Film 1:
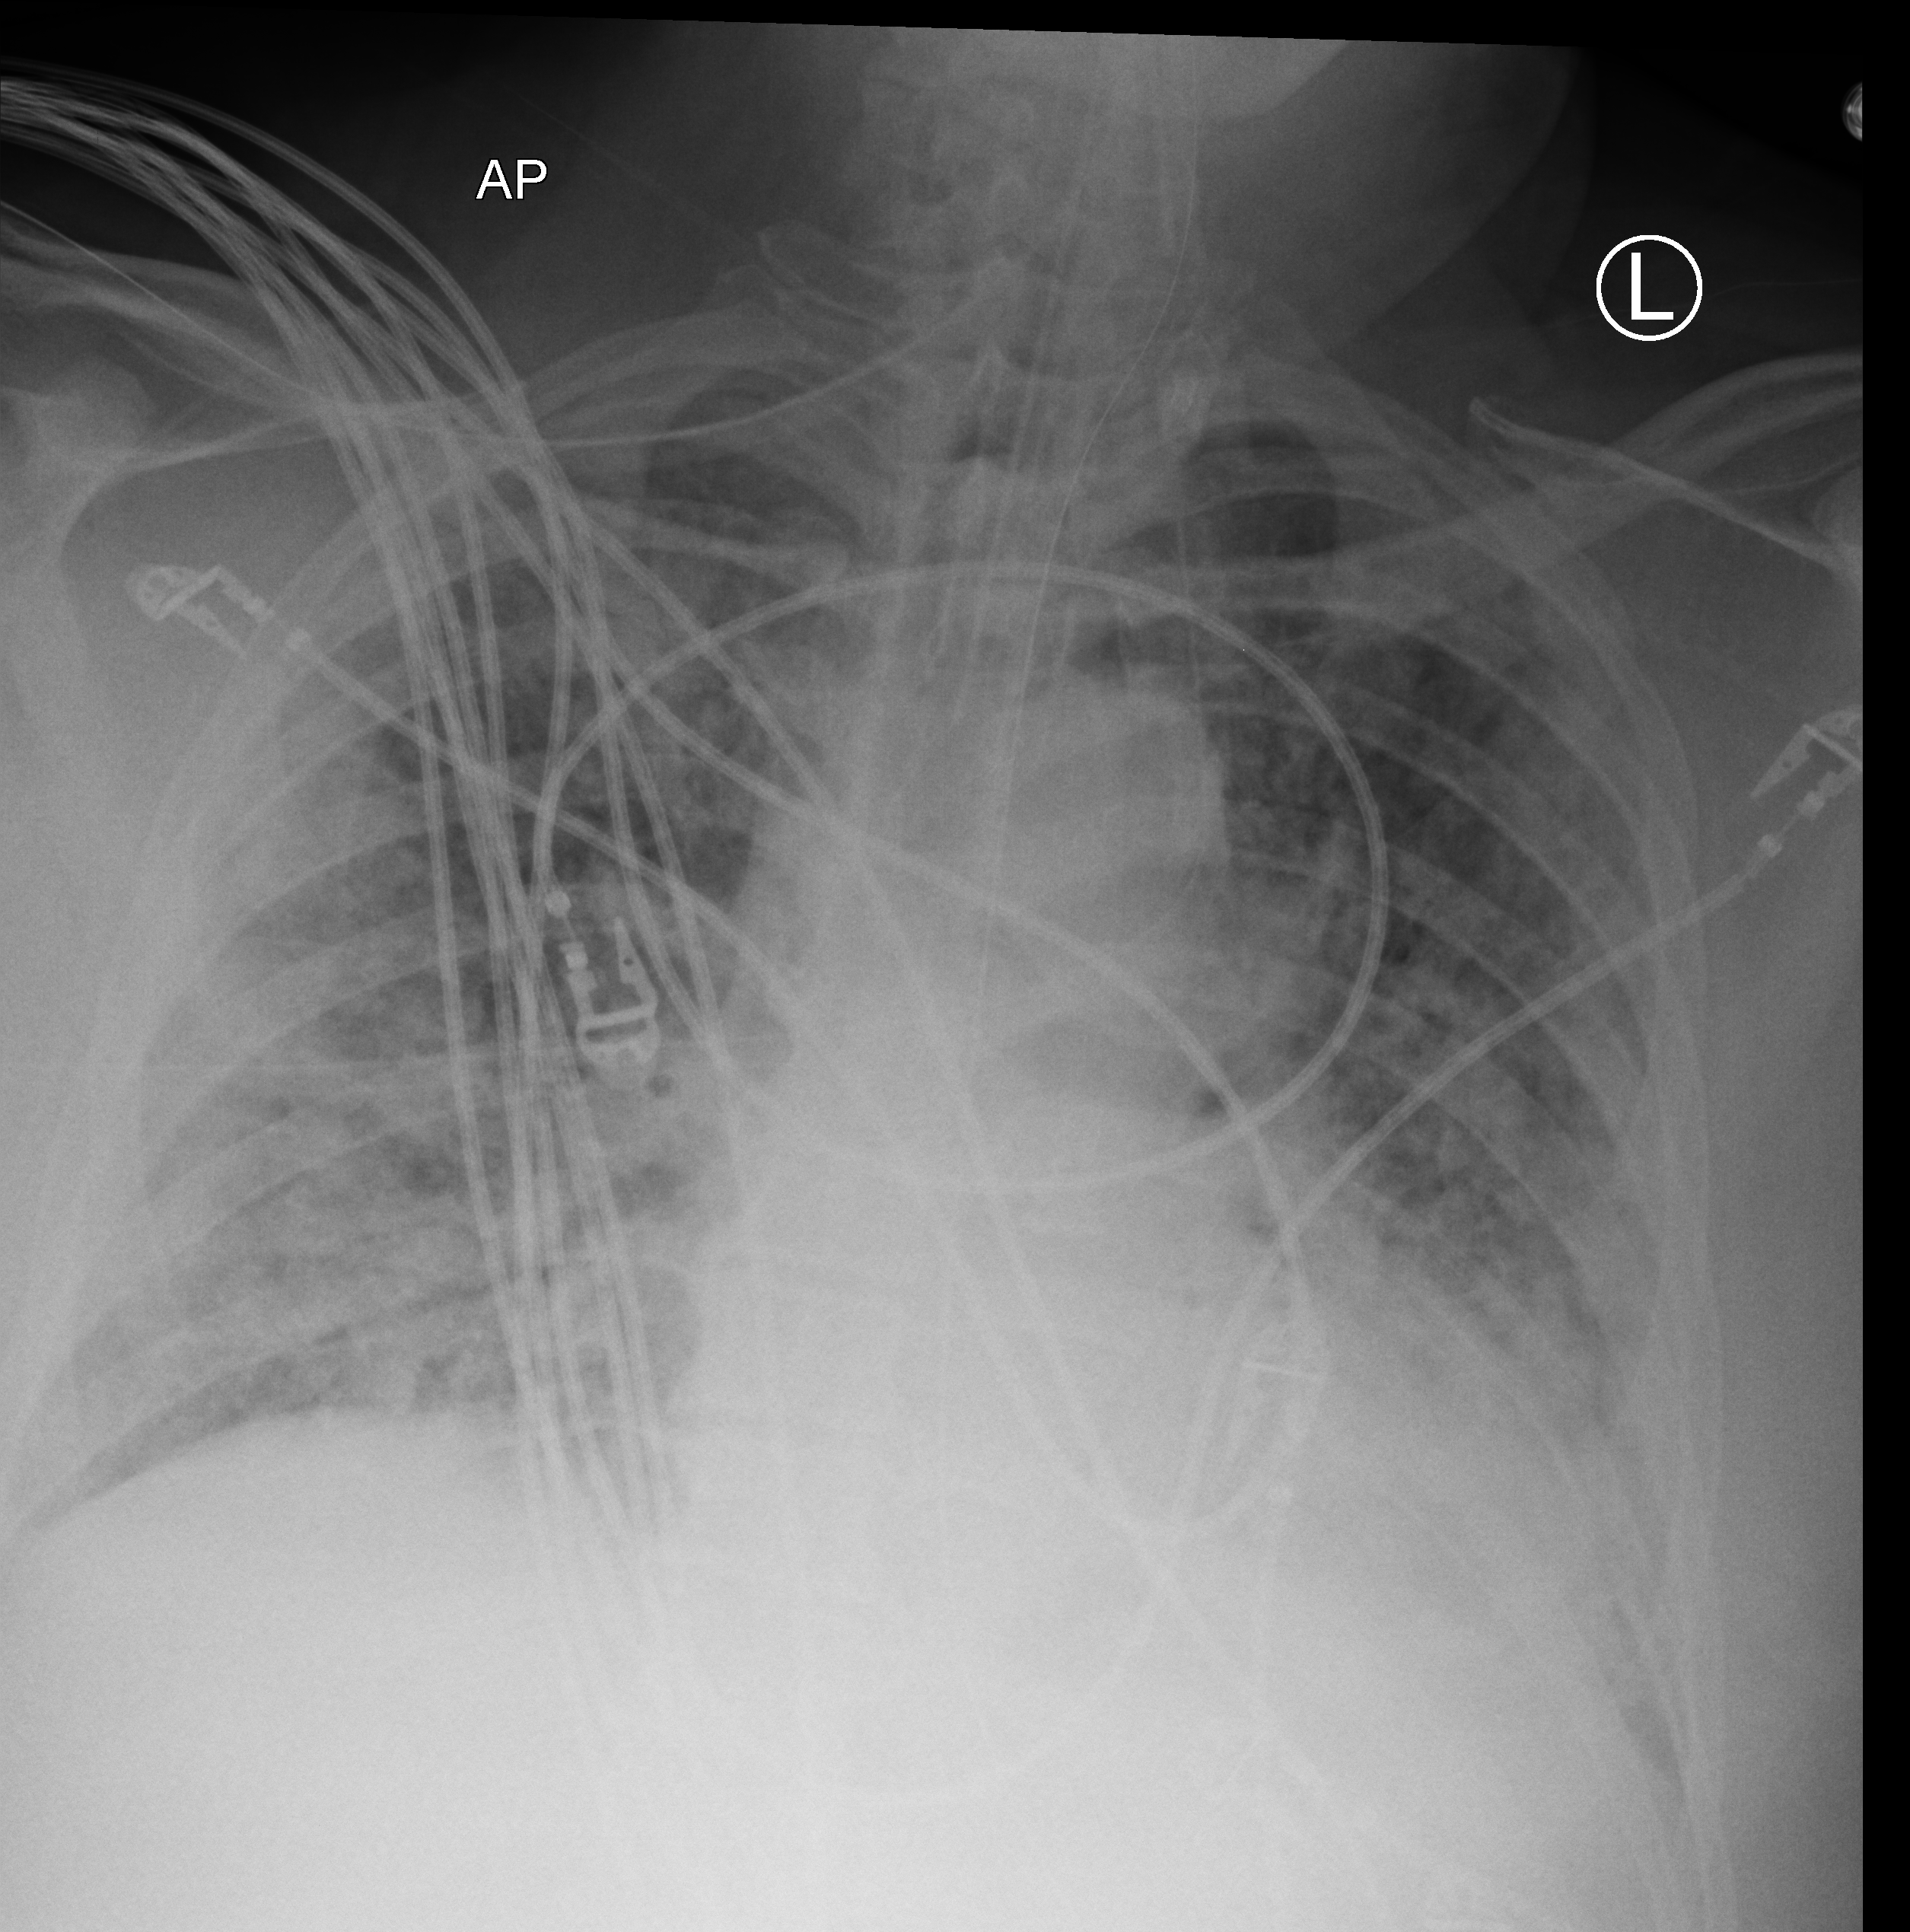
Chest X-ray, frontal view.
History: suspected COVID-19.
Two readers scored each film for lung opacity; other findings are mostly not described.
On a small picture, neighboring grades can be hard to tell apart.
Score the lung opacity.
Right lung: mixed opacity, mostly consolidation, involving over 75%. Left lung: mixed opacity, mostly consolidation, involving over 75%.
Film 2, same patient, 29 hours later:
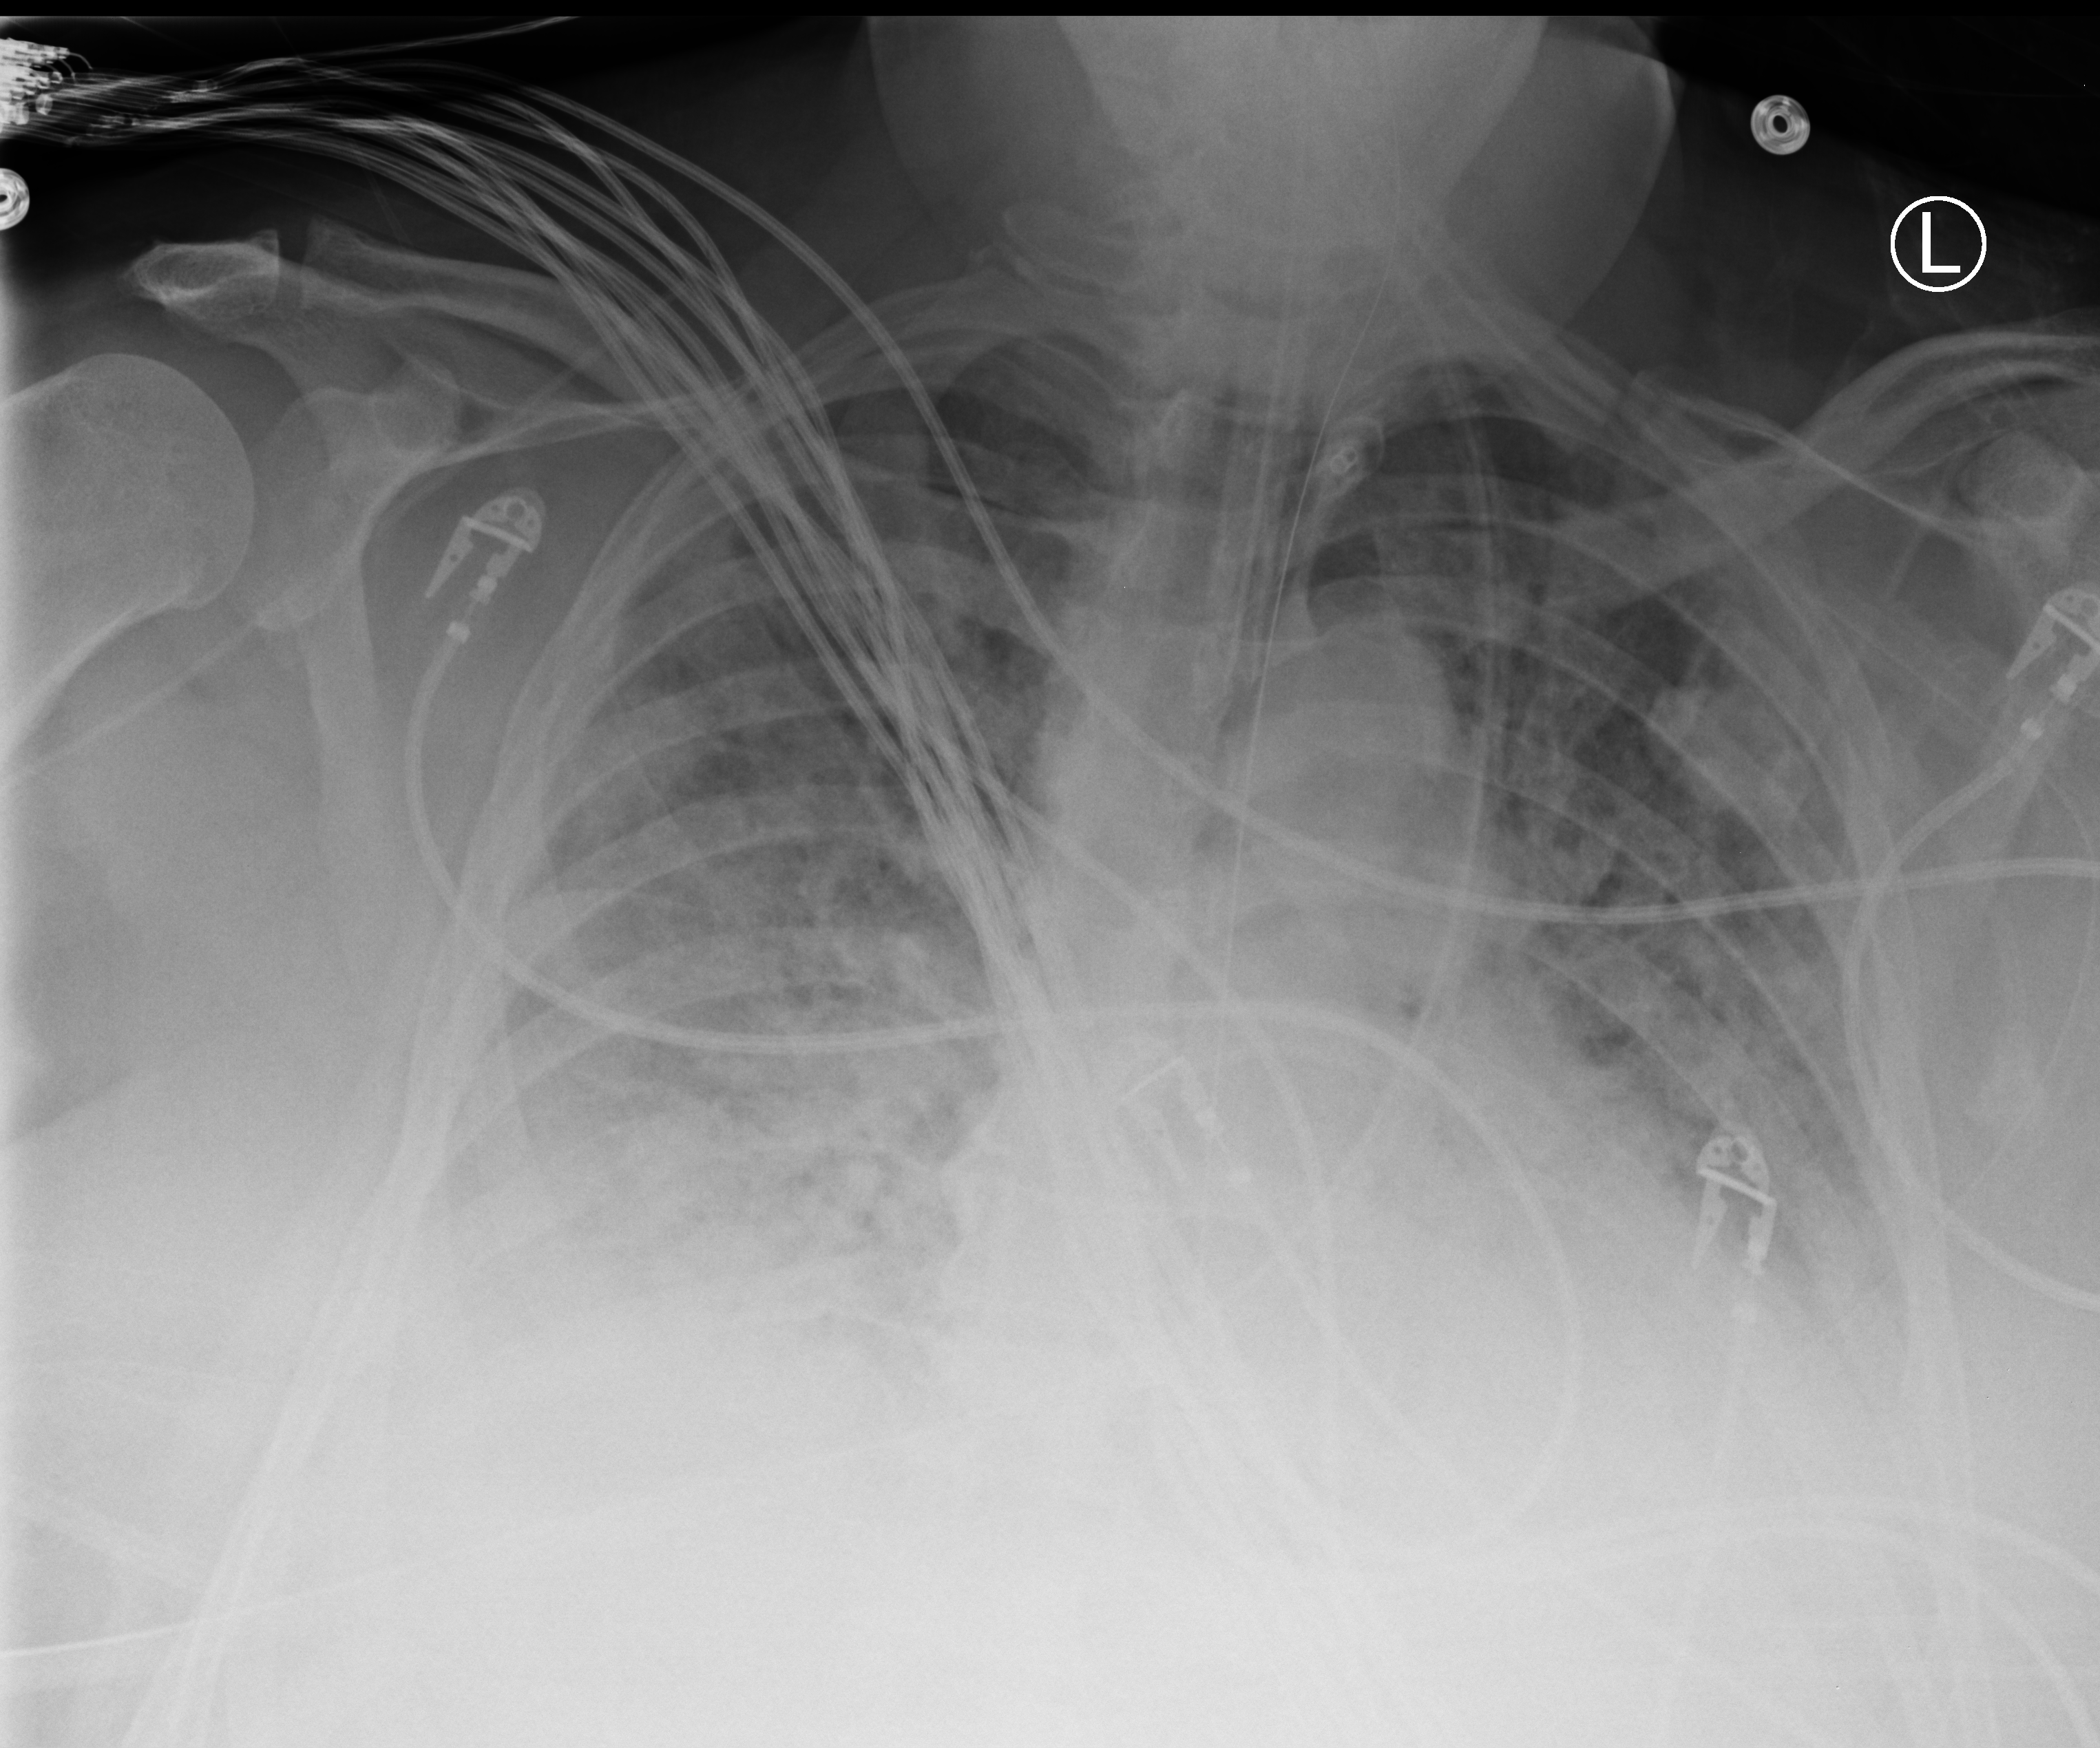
Right lung: mixed opacity, mostly consolidation, involving over 75%. Left lung: mixed opacity, mostly consolidation, involving over 75%.
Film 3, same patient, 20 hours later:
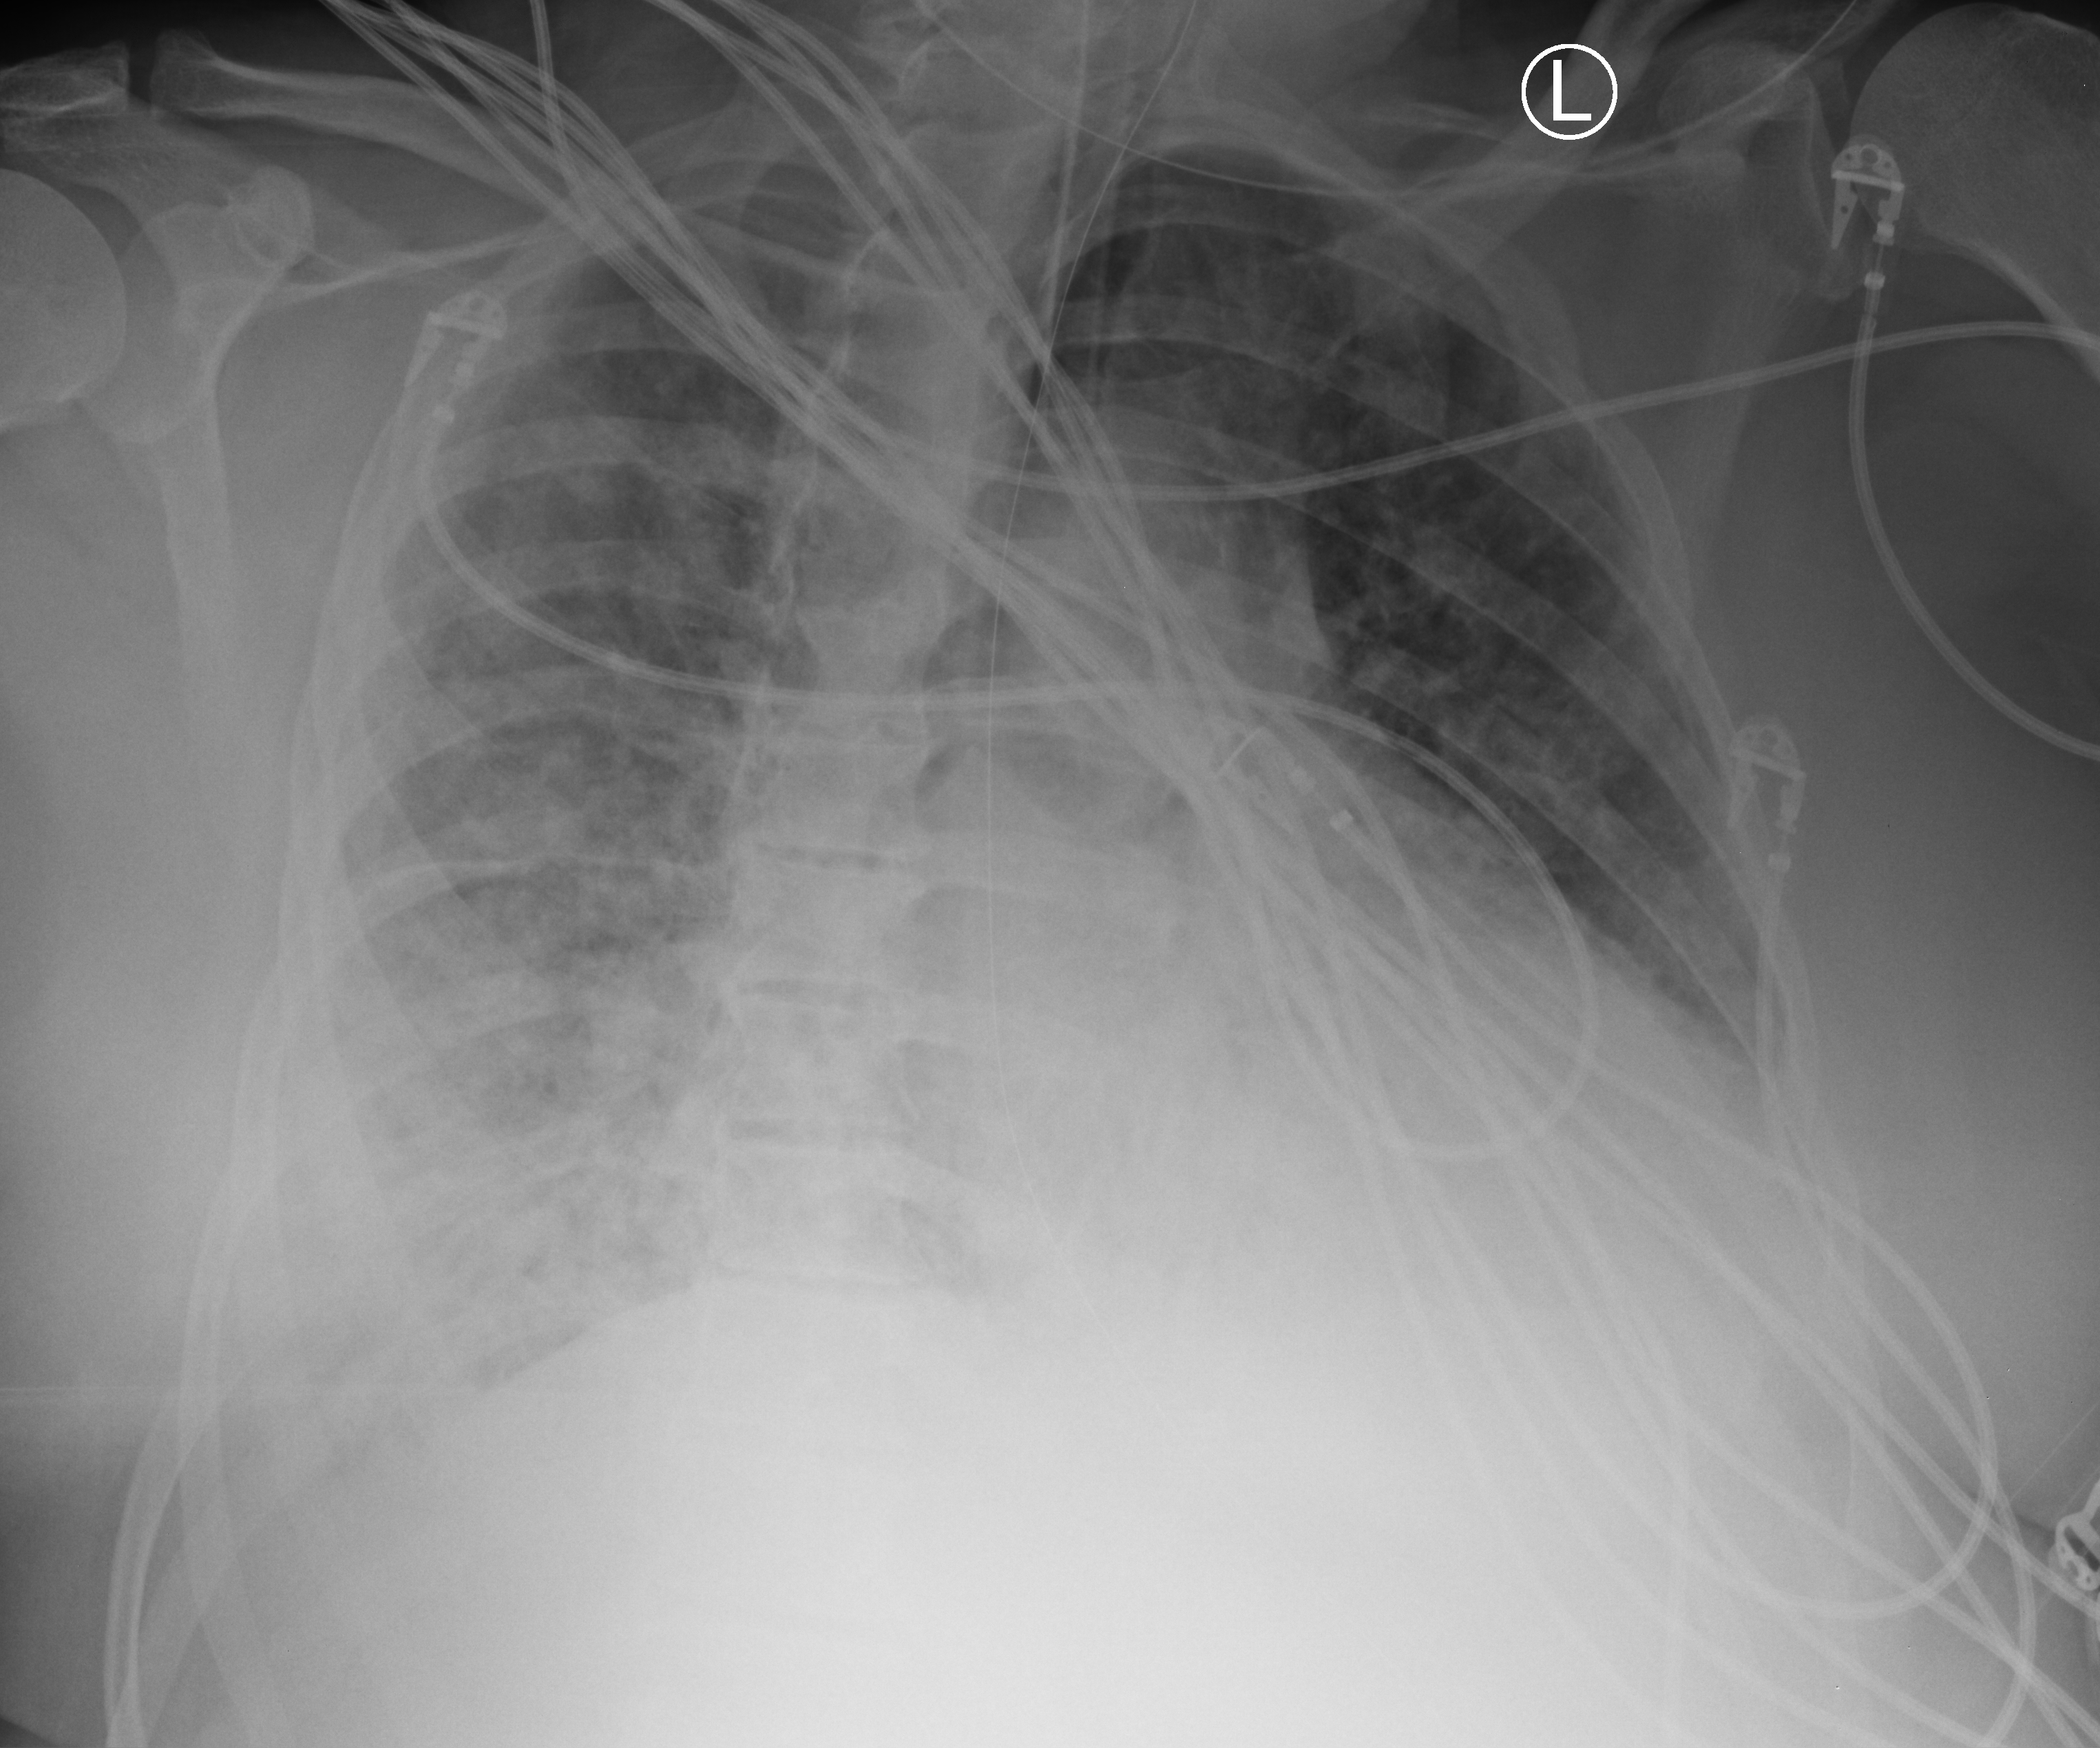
Right lung: mixed opacity, mostly consolidation, involving over 75%. Left lung: mixed opacity, mostly consolidation, involving over 75%.
The first and last films have the same mean total extent, 8 of 8.